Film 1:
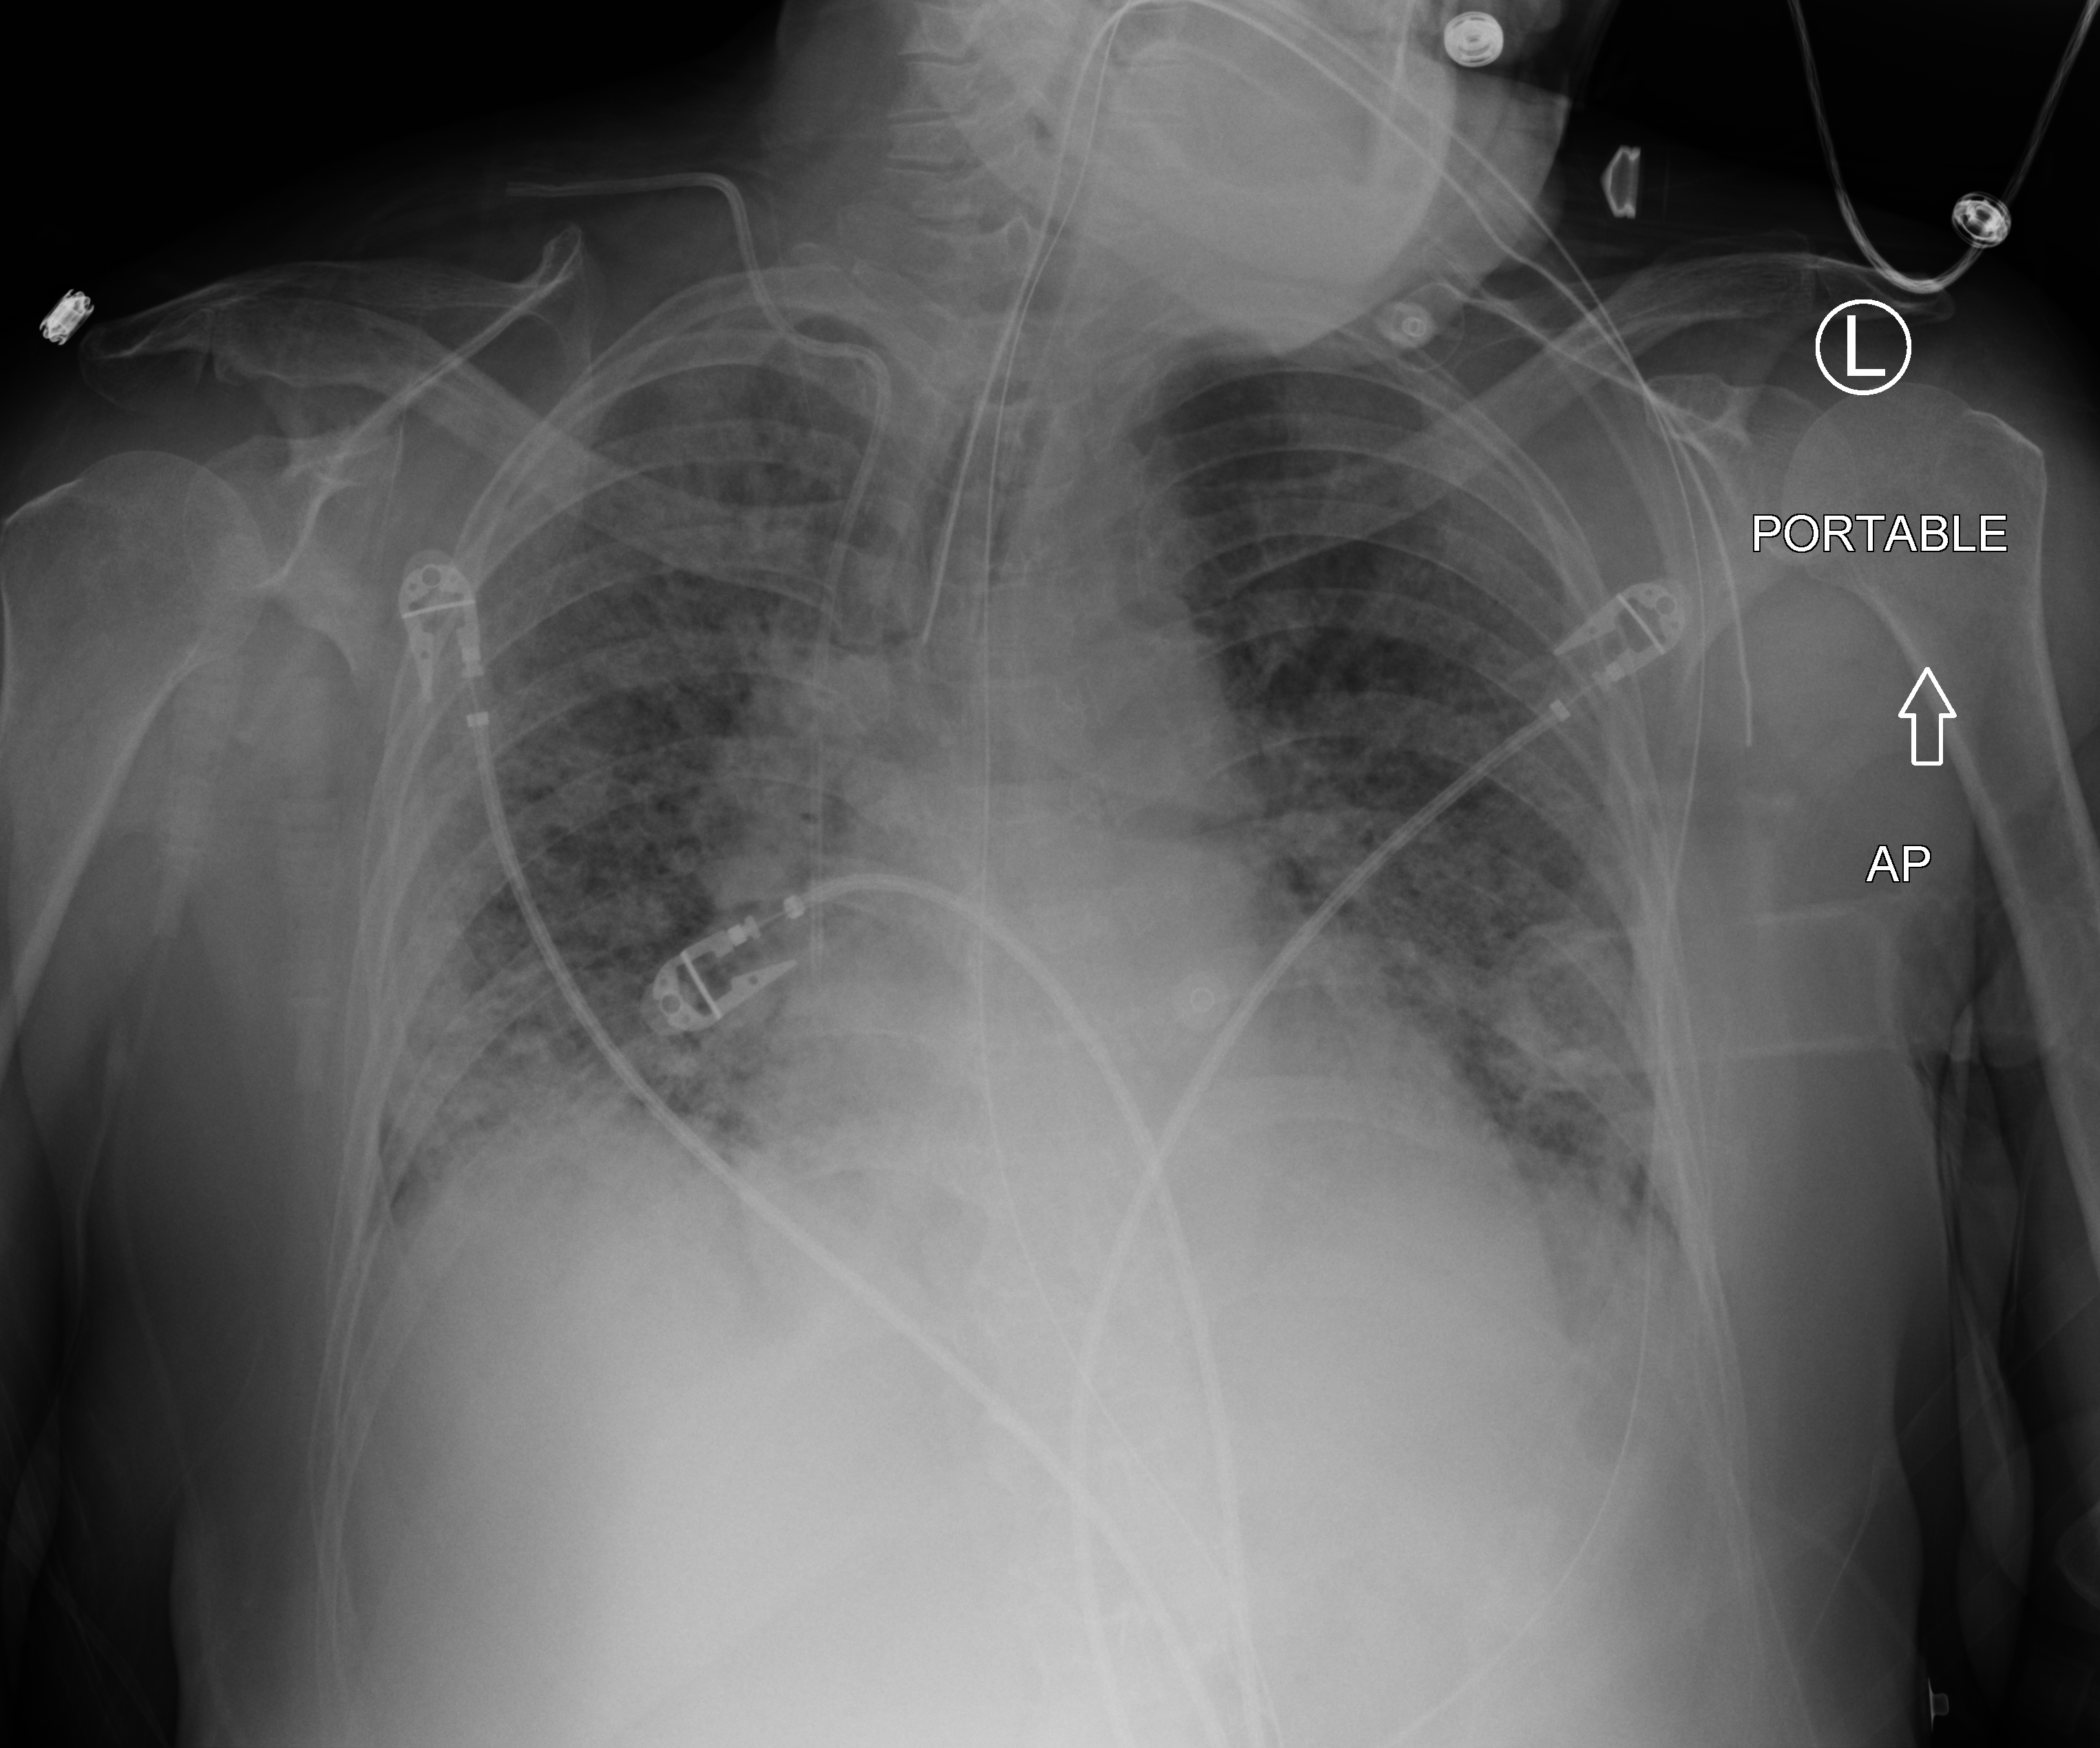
Chest X-ray, frontal view.
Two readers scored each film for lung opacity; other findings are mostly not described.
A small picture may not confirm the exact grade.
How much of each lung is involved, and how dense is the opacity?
Right lung: one reader saw mixed opacity, mostly consolidation, involving over 75%; the other saw mixed opacity, mostly ground-glass, involving over 75%. Left lung: one reader saw mixed opacity, mostly consolidation, involving 51–75%; the other saw mixed opacity, mostly ground-glass, involving 51–75%.
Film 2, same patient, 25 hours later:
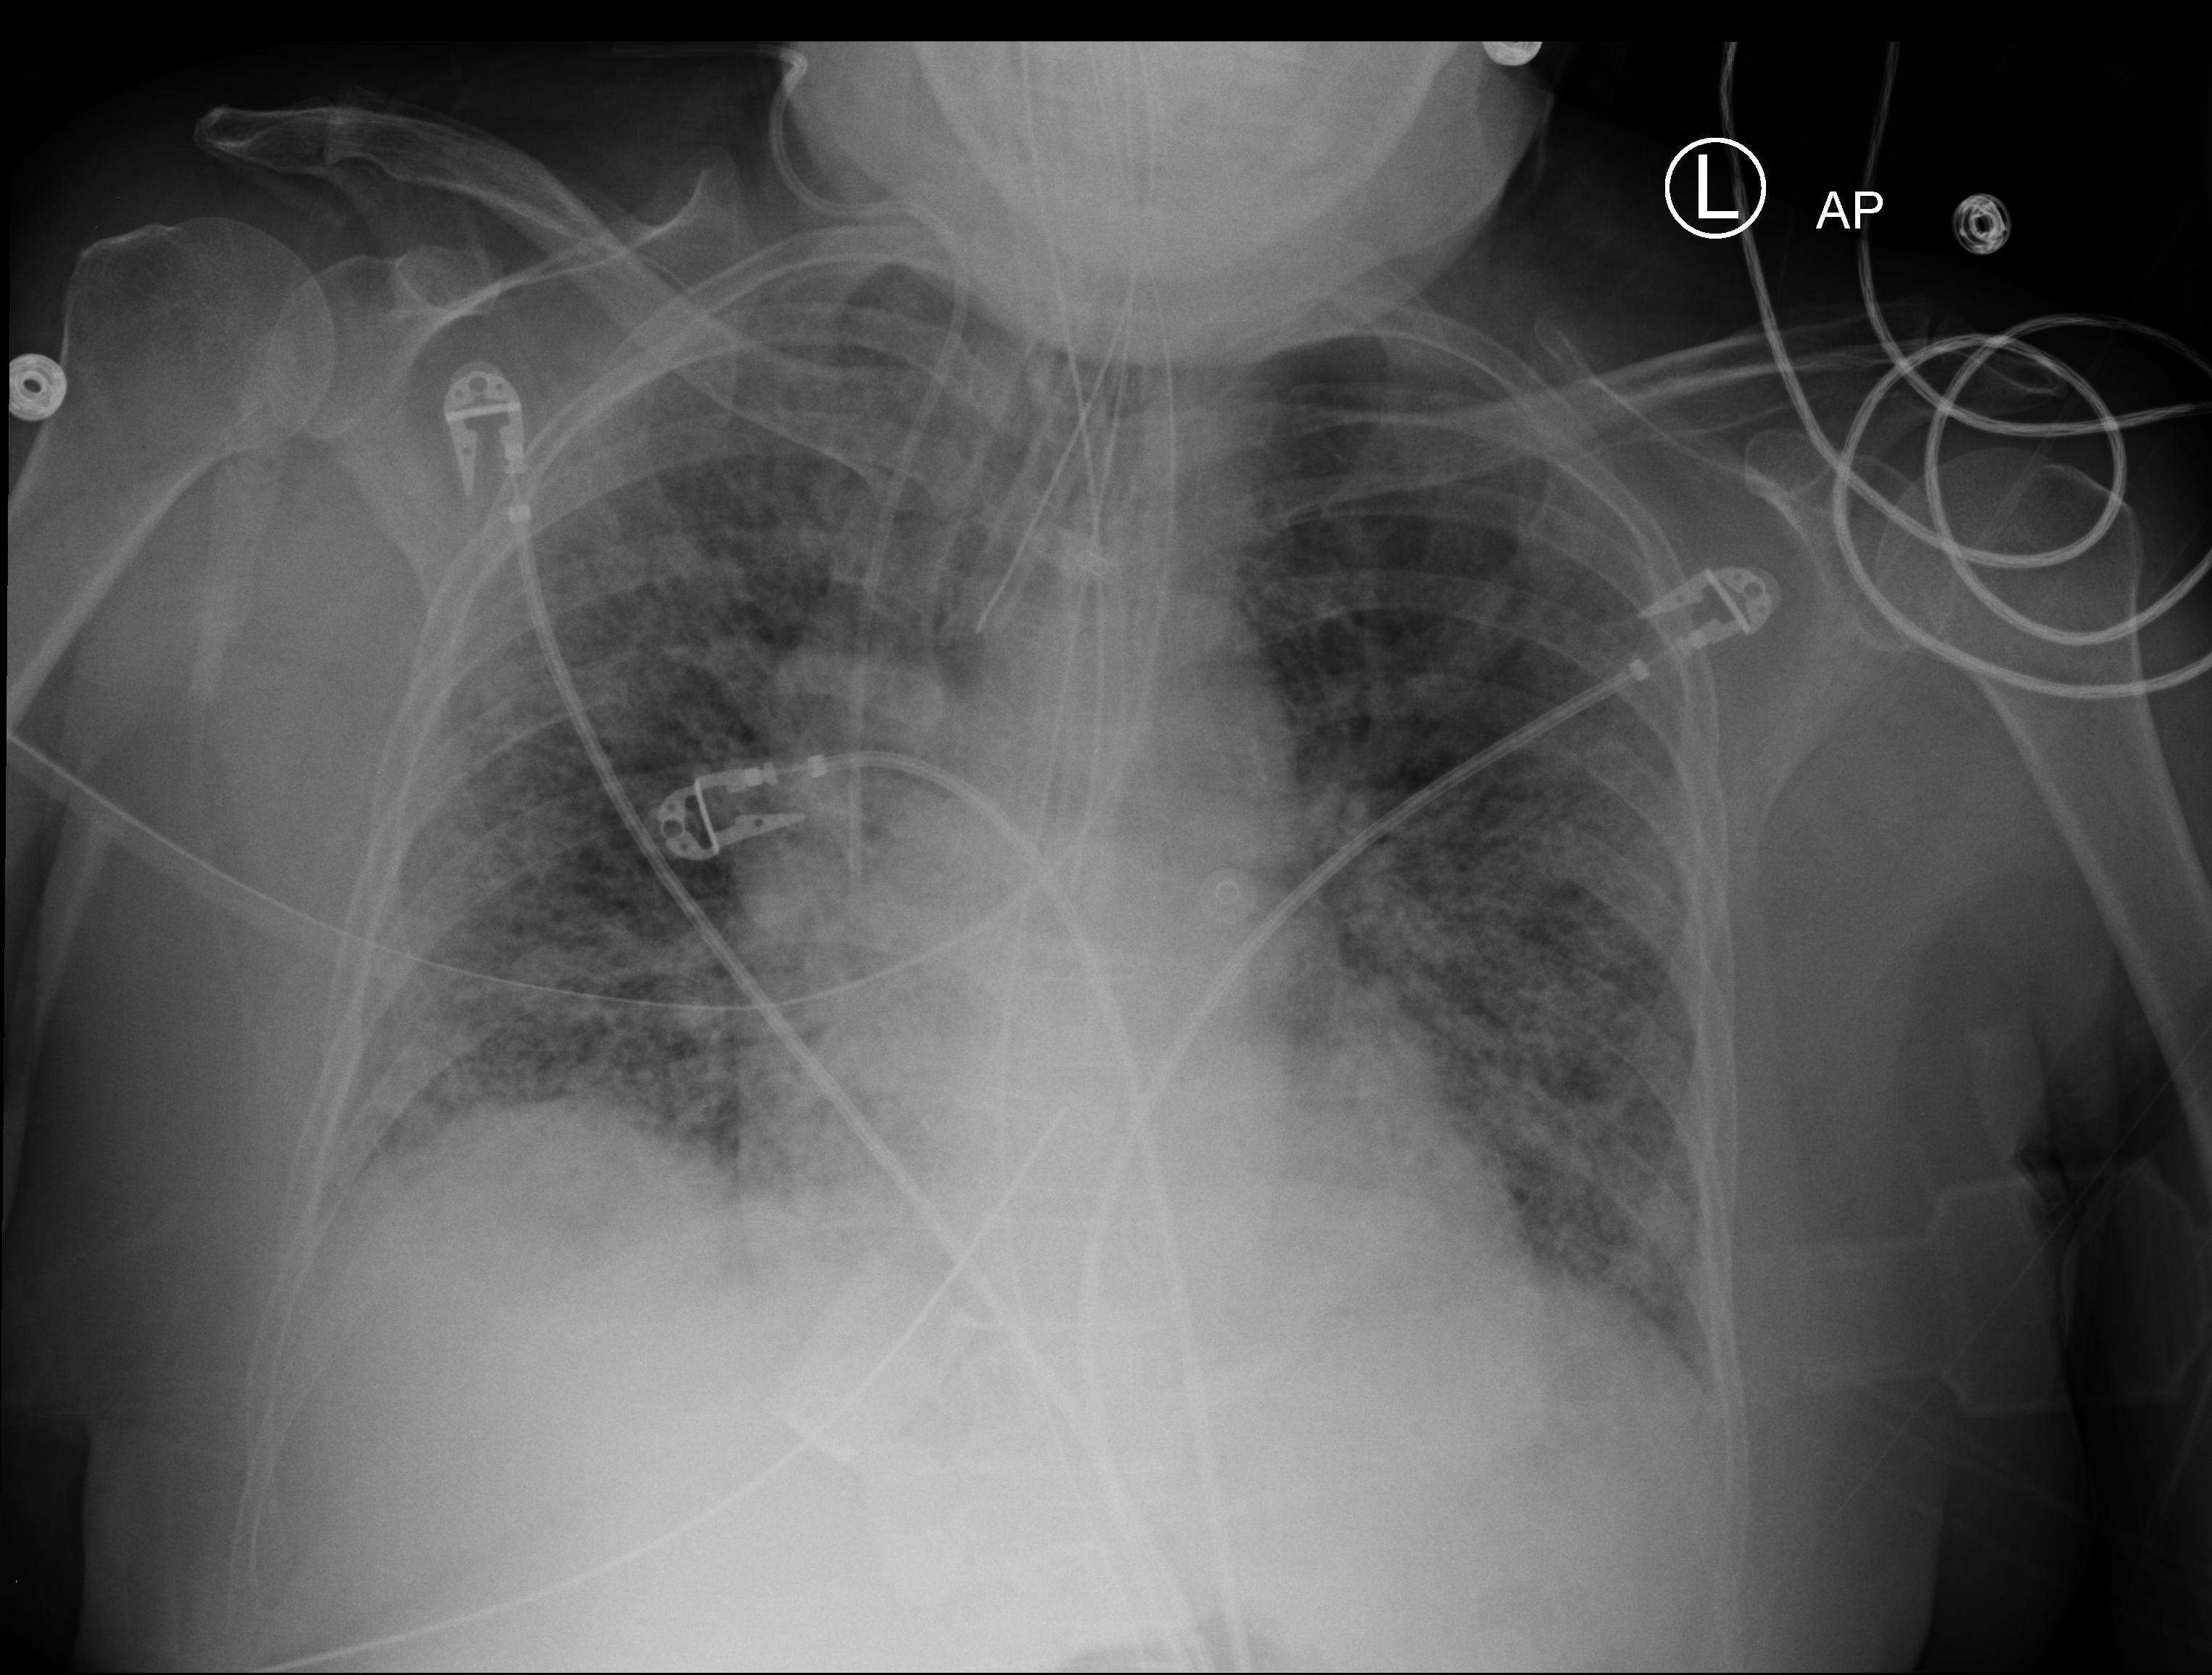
Right lung: one reader saw mixed opacity, mostly consolidation, involving 51–75%; the other saw mixed opacity, mostly ground-glass, involving over 75%. Left lung: one reader saw mixed opacity, mostly consolidation, involving 51–75%; the other saw mixed opacity, mostly ground-glass, involving 51–75%.
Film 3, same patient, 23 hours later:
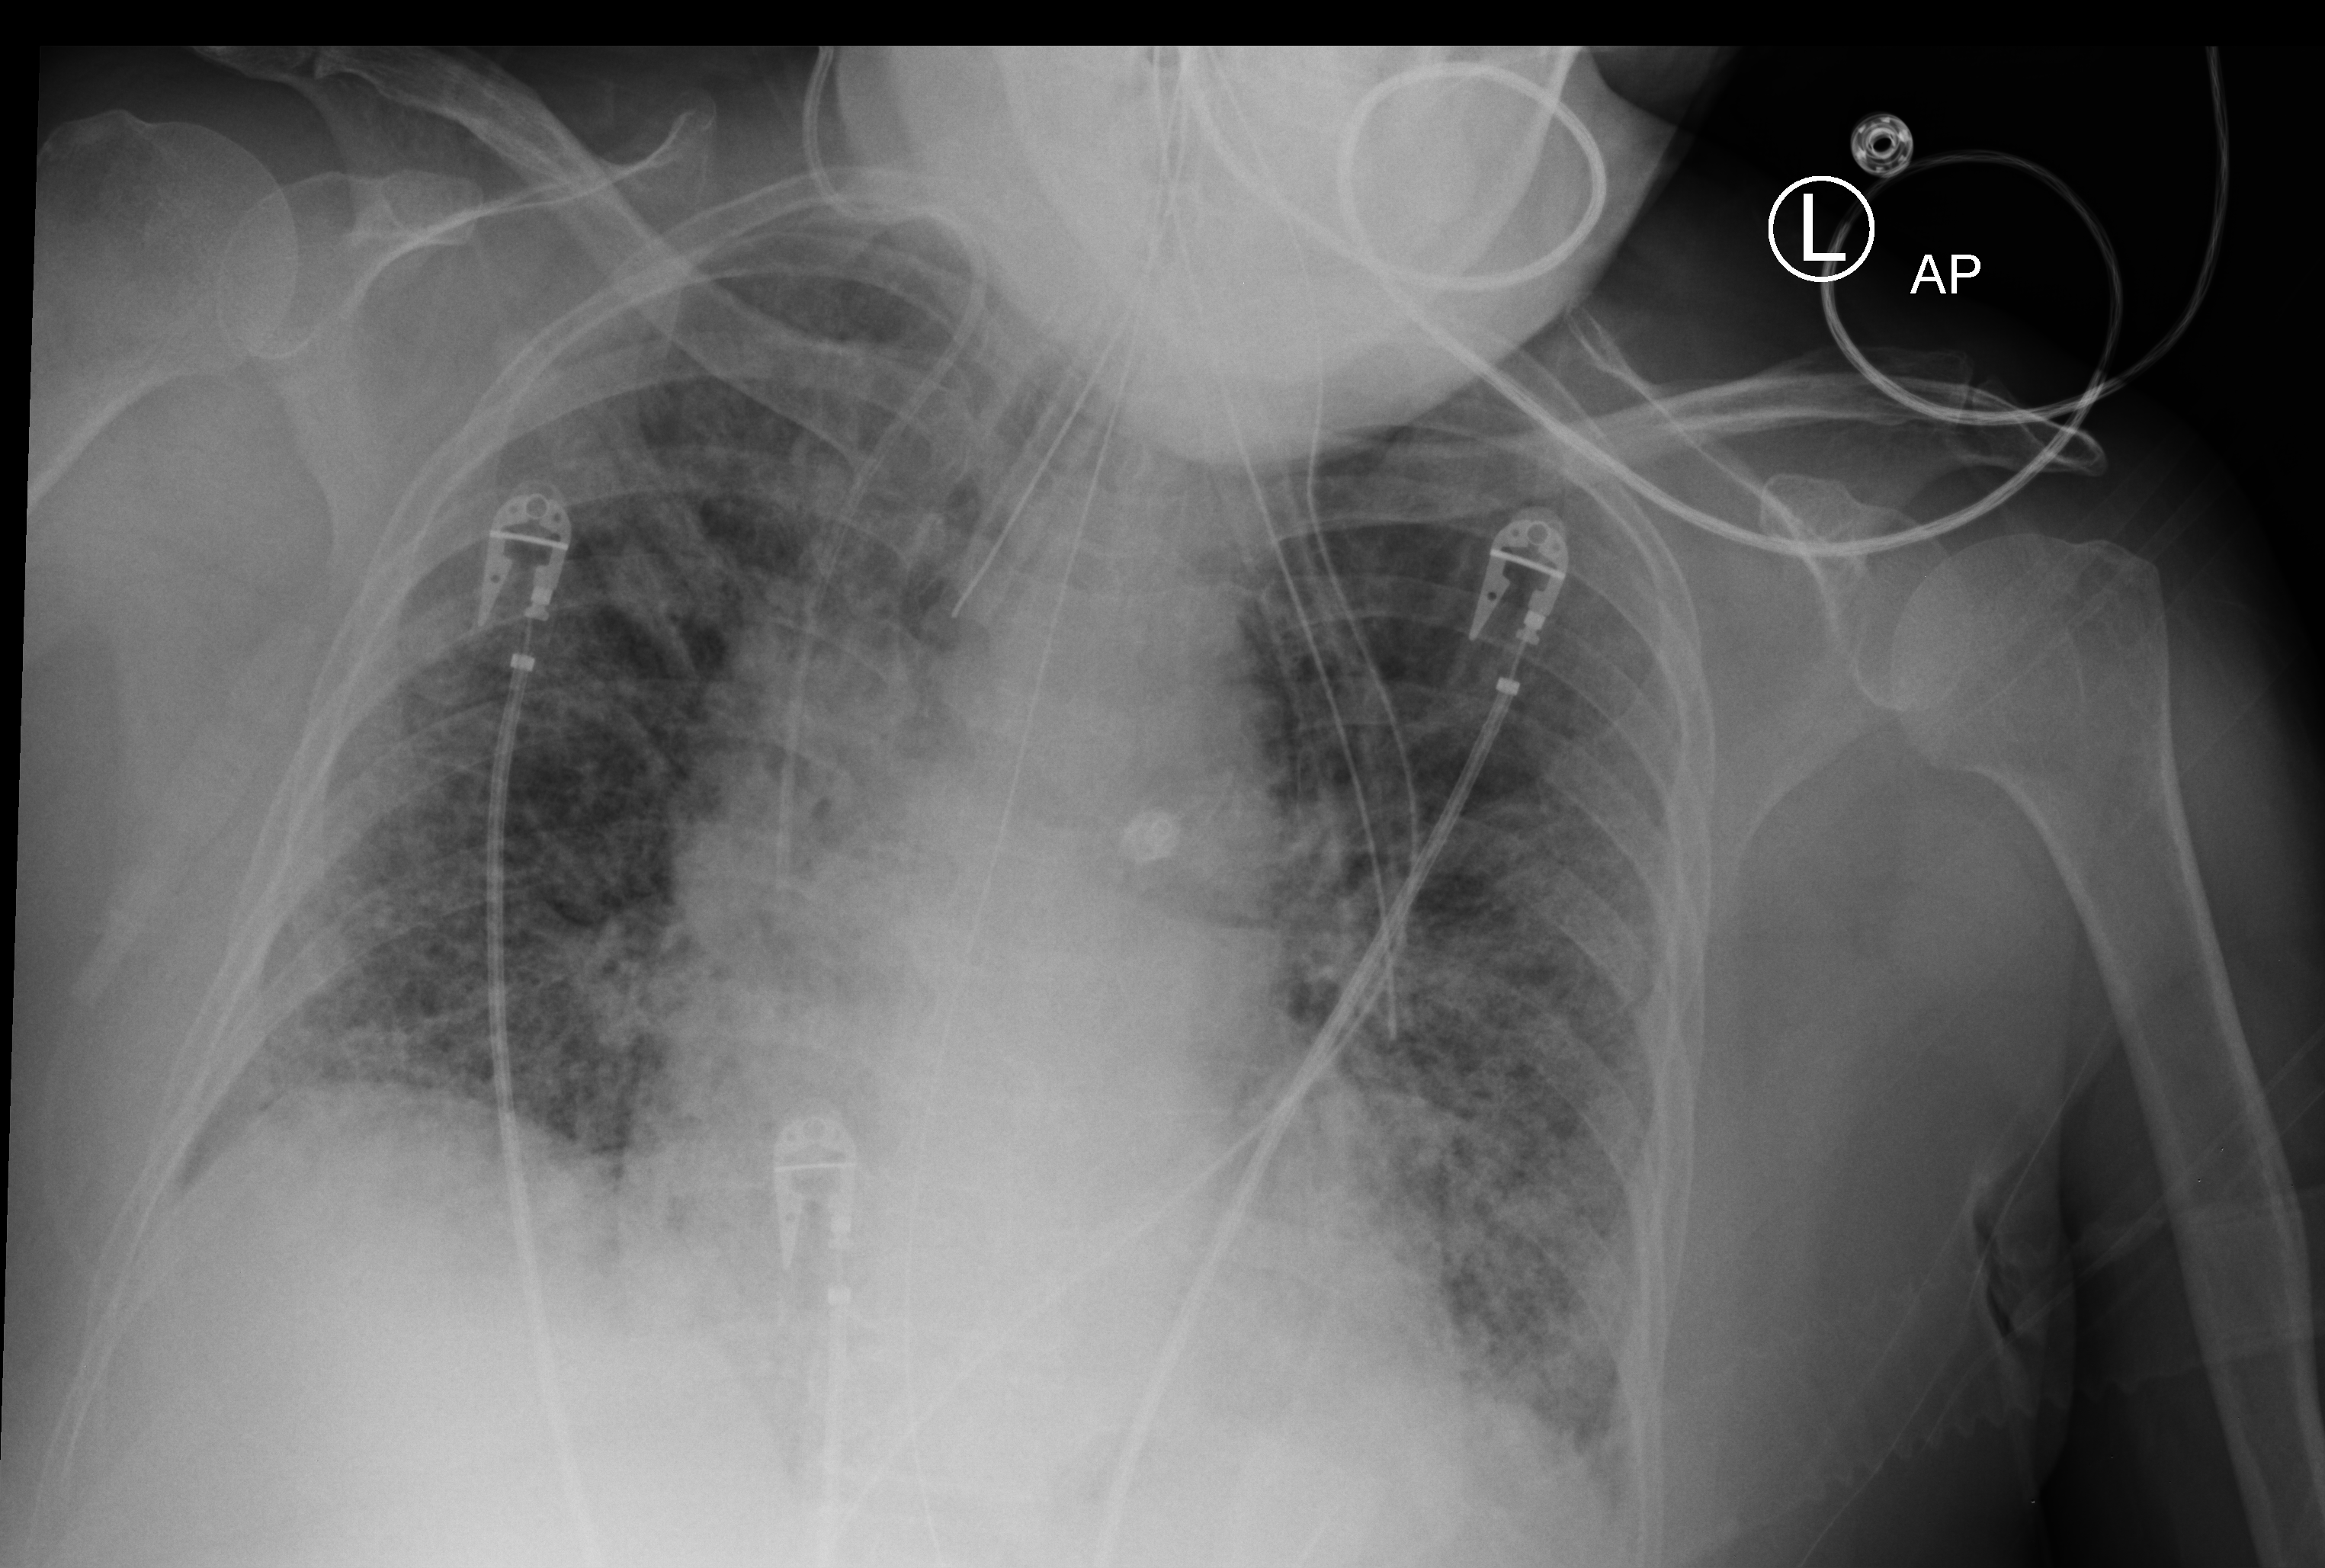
Right lung: one reader saw mixed opacity, mostly consolidation, involving 51–75%; the other saw mixed opacity, mostly ground-glass, involving over 75%. Left lung: one reader saw mixed opacity, mostly consolidation, involving 51–75%; the other saw mixed opacity, mostly ground-glass, involving 51–75%.
From the first film to the last, mean total extent fell from 7 to 6.5 of 8.